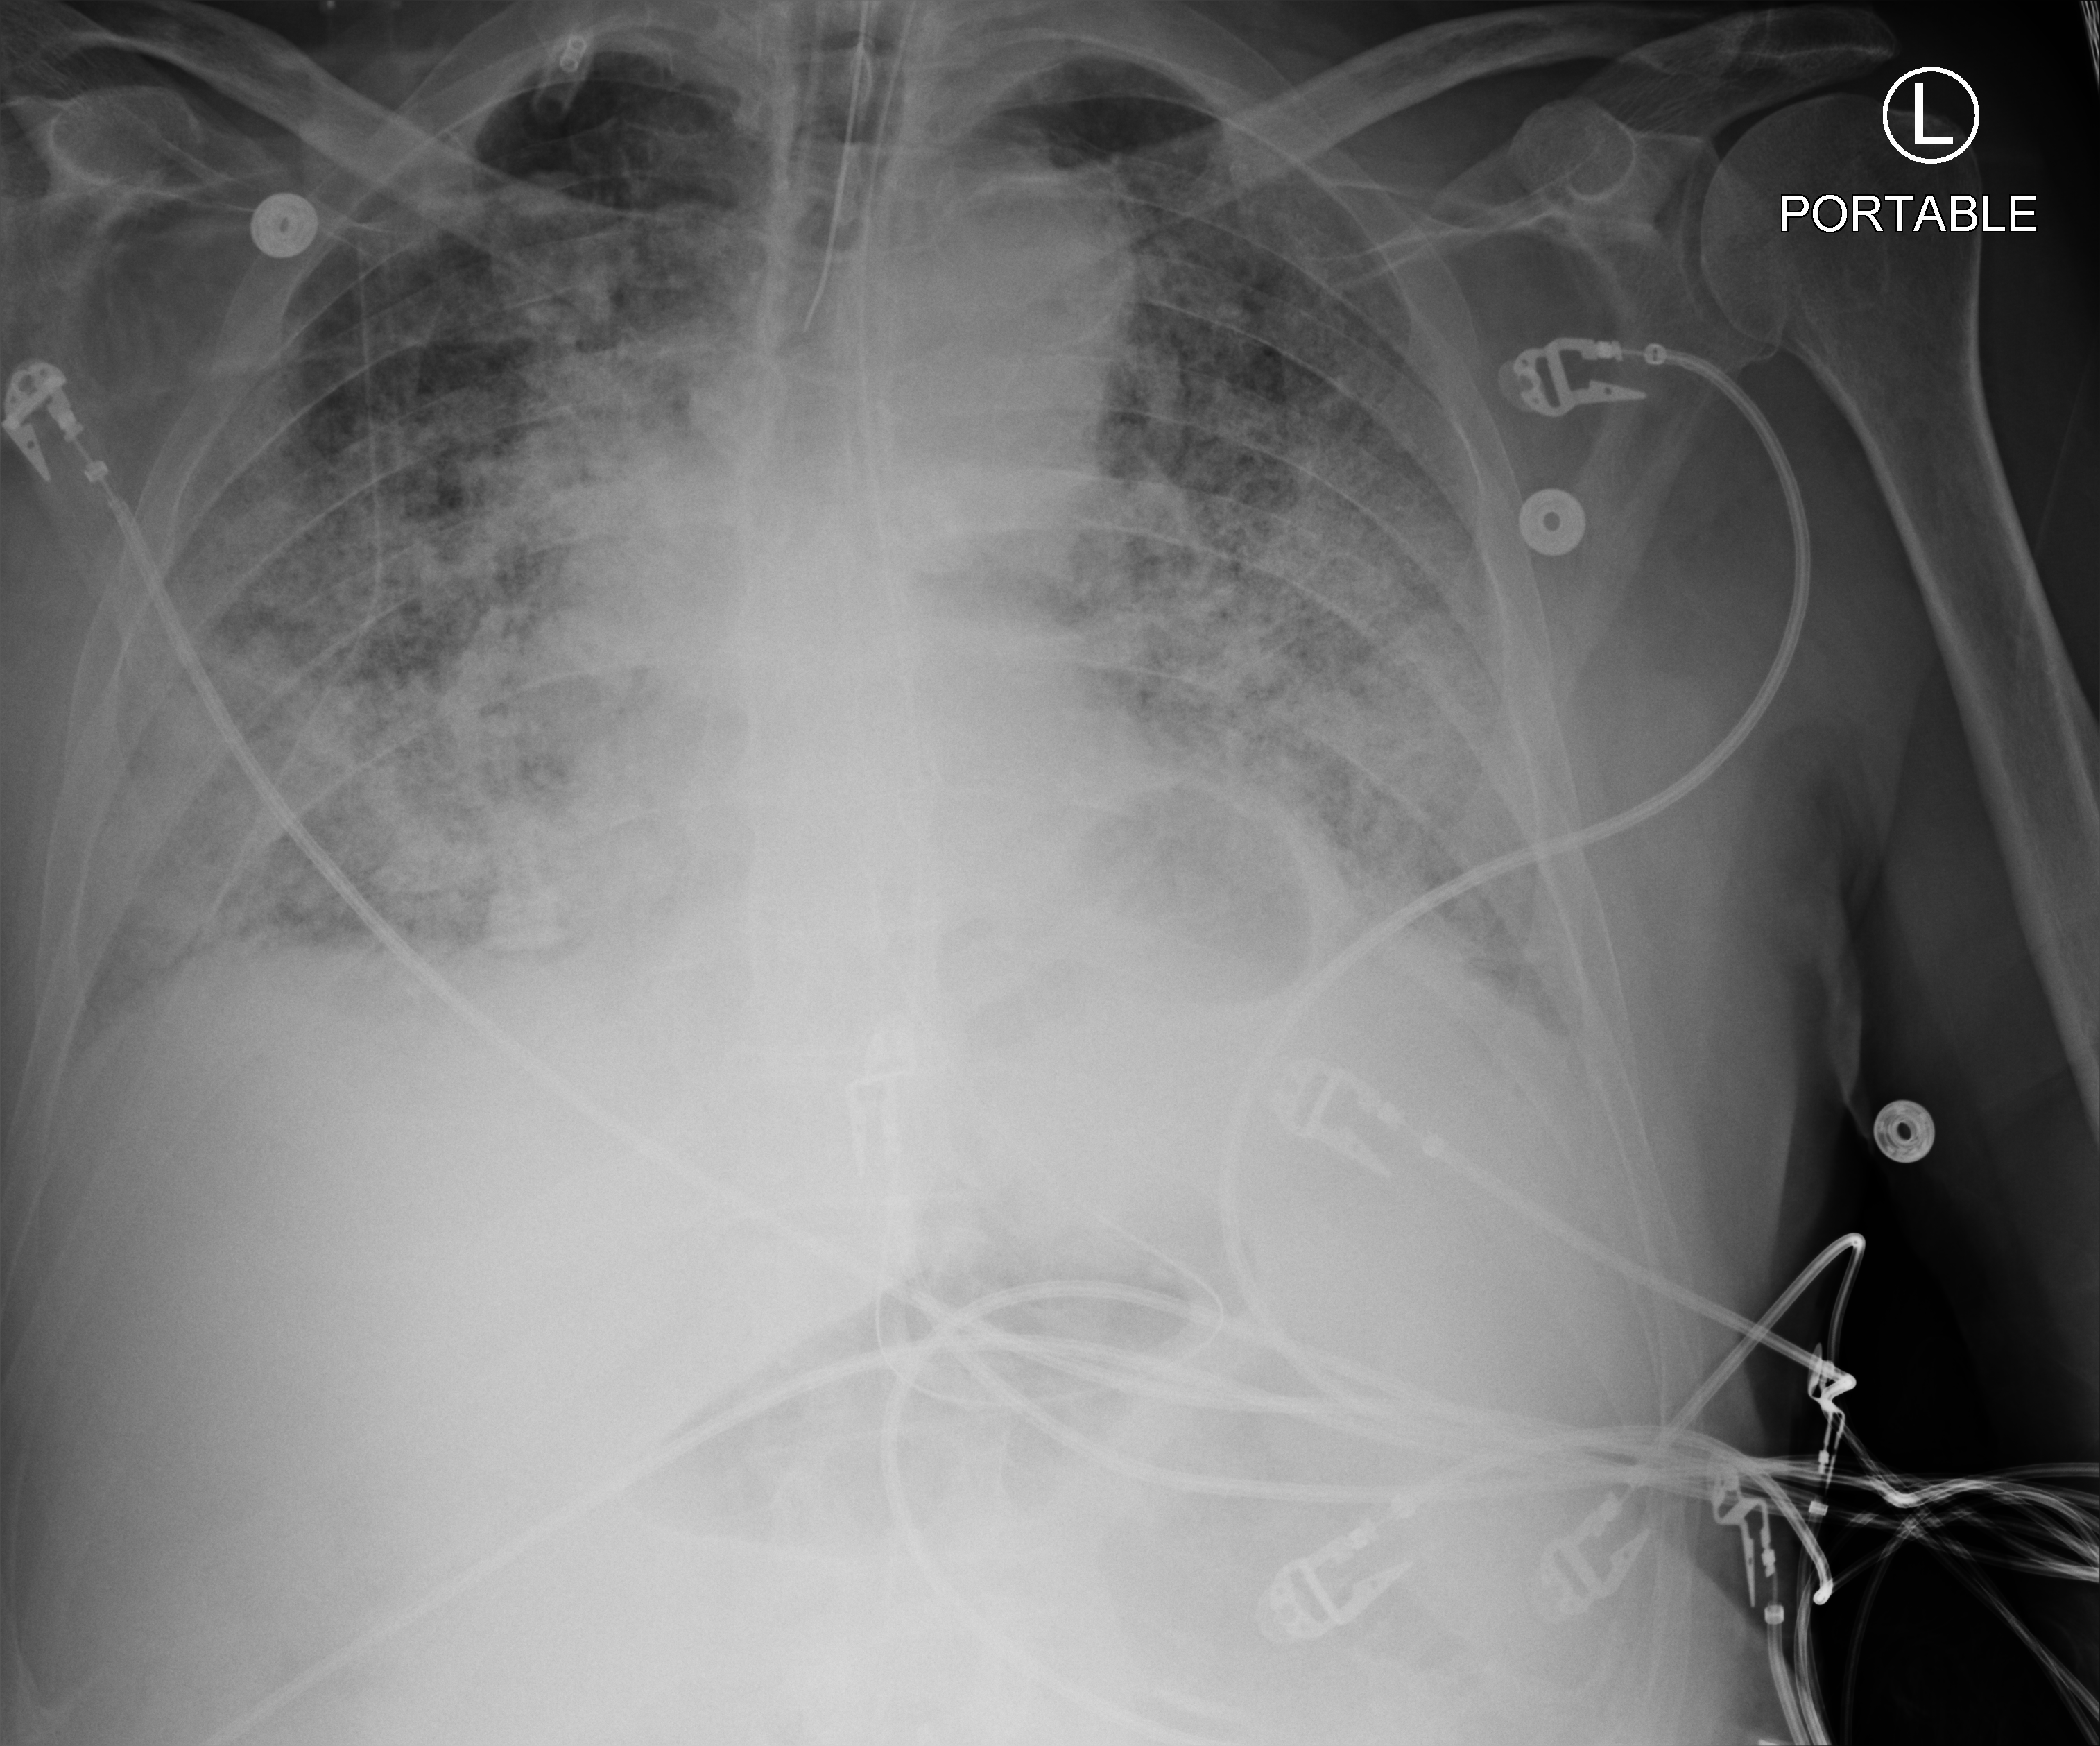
Frontal chest radiograph.
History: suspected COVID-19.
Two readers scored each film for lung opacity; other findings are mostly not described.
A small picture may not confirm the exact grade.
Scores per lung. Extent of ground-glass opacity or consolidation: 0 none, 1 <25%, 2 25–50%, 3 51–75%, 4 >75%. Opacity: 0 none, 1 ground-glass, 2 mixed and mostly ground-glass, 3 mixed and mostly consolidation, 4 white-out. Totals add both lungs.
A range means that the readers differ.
Right lung extent 4, opacity 2; left lung extent 4, opacity 3. Mean totals: extent 8 of 8, opacity 5 of 8.